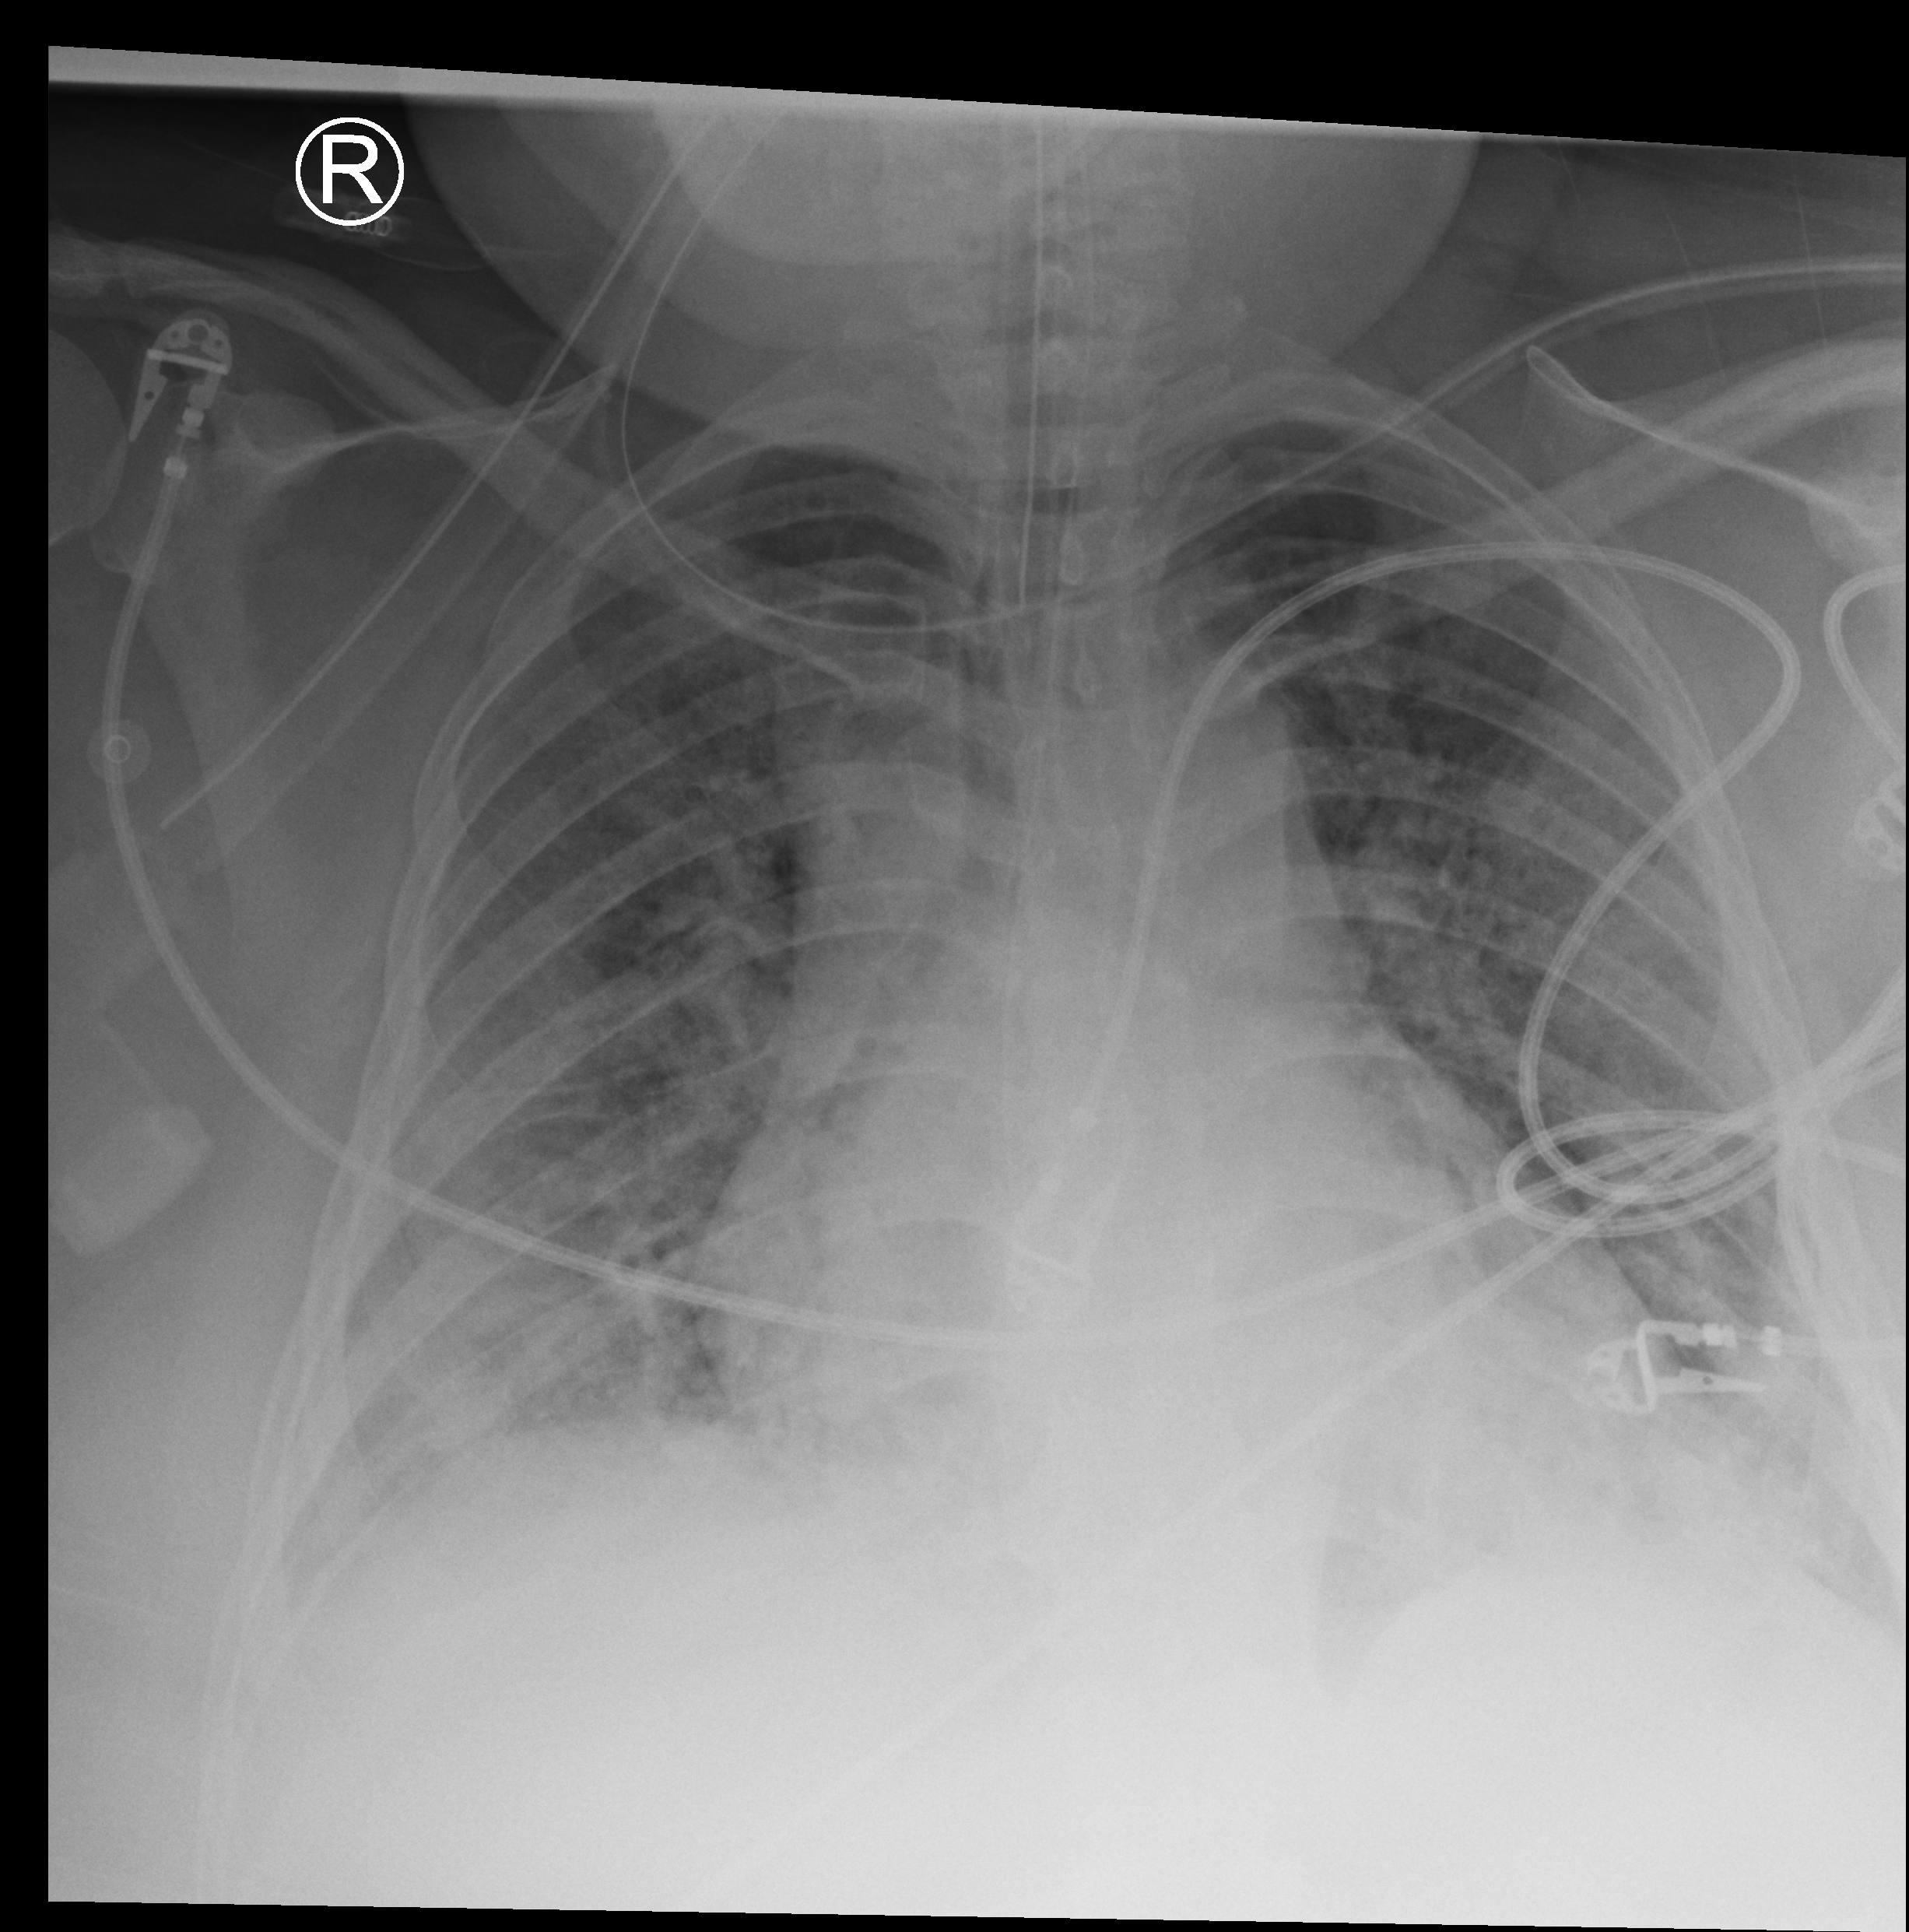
Chest X-ray, frontal view.
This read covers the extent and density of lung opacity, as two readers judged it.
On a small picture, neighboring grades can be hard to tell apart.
One reader only: extent right 4, left 4; opacity right 2, left 2 (each 0–4).